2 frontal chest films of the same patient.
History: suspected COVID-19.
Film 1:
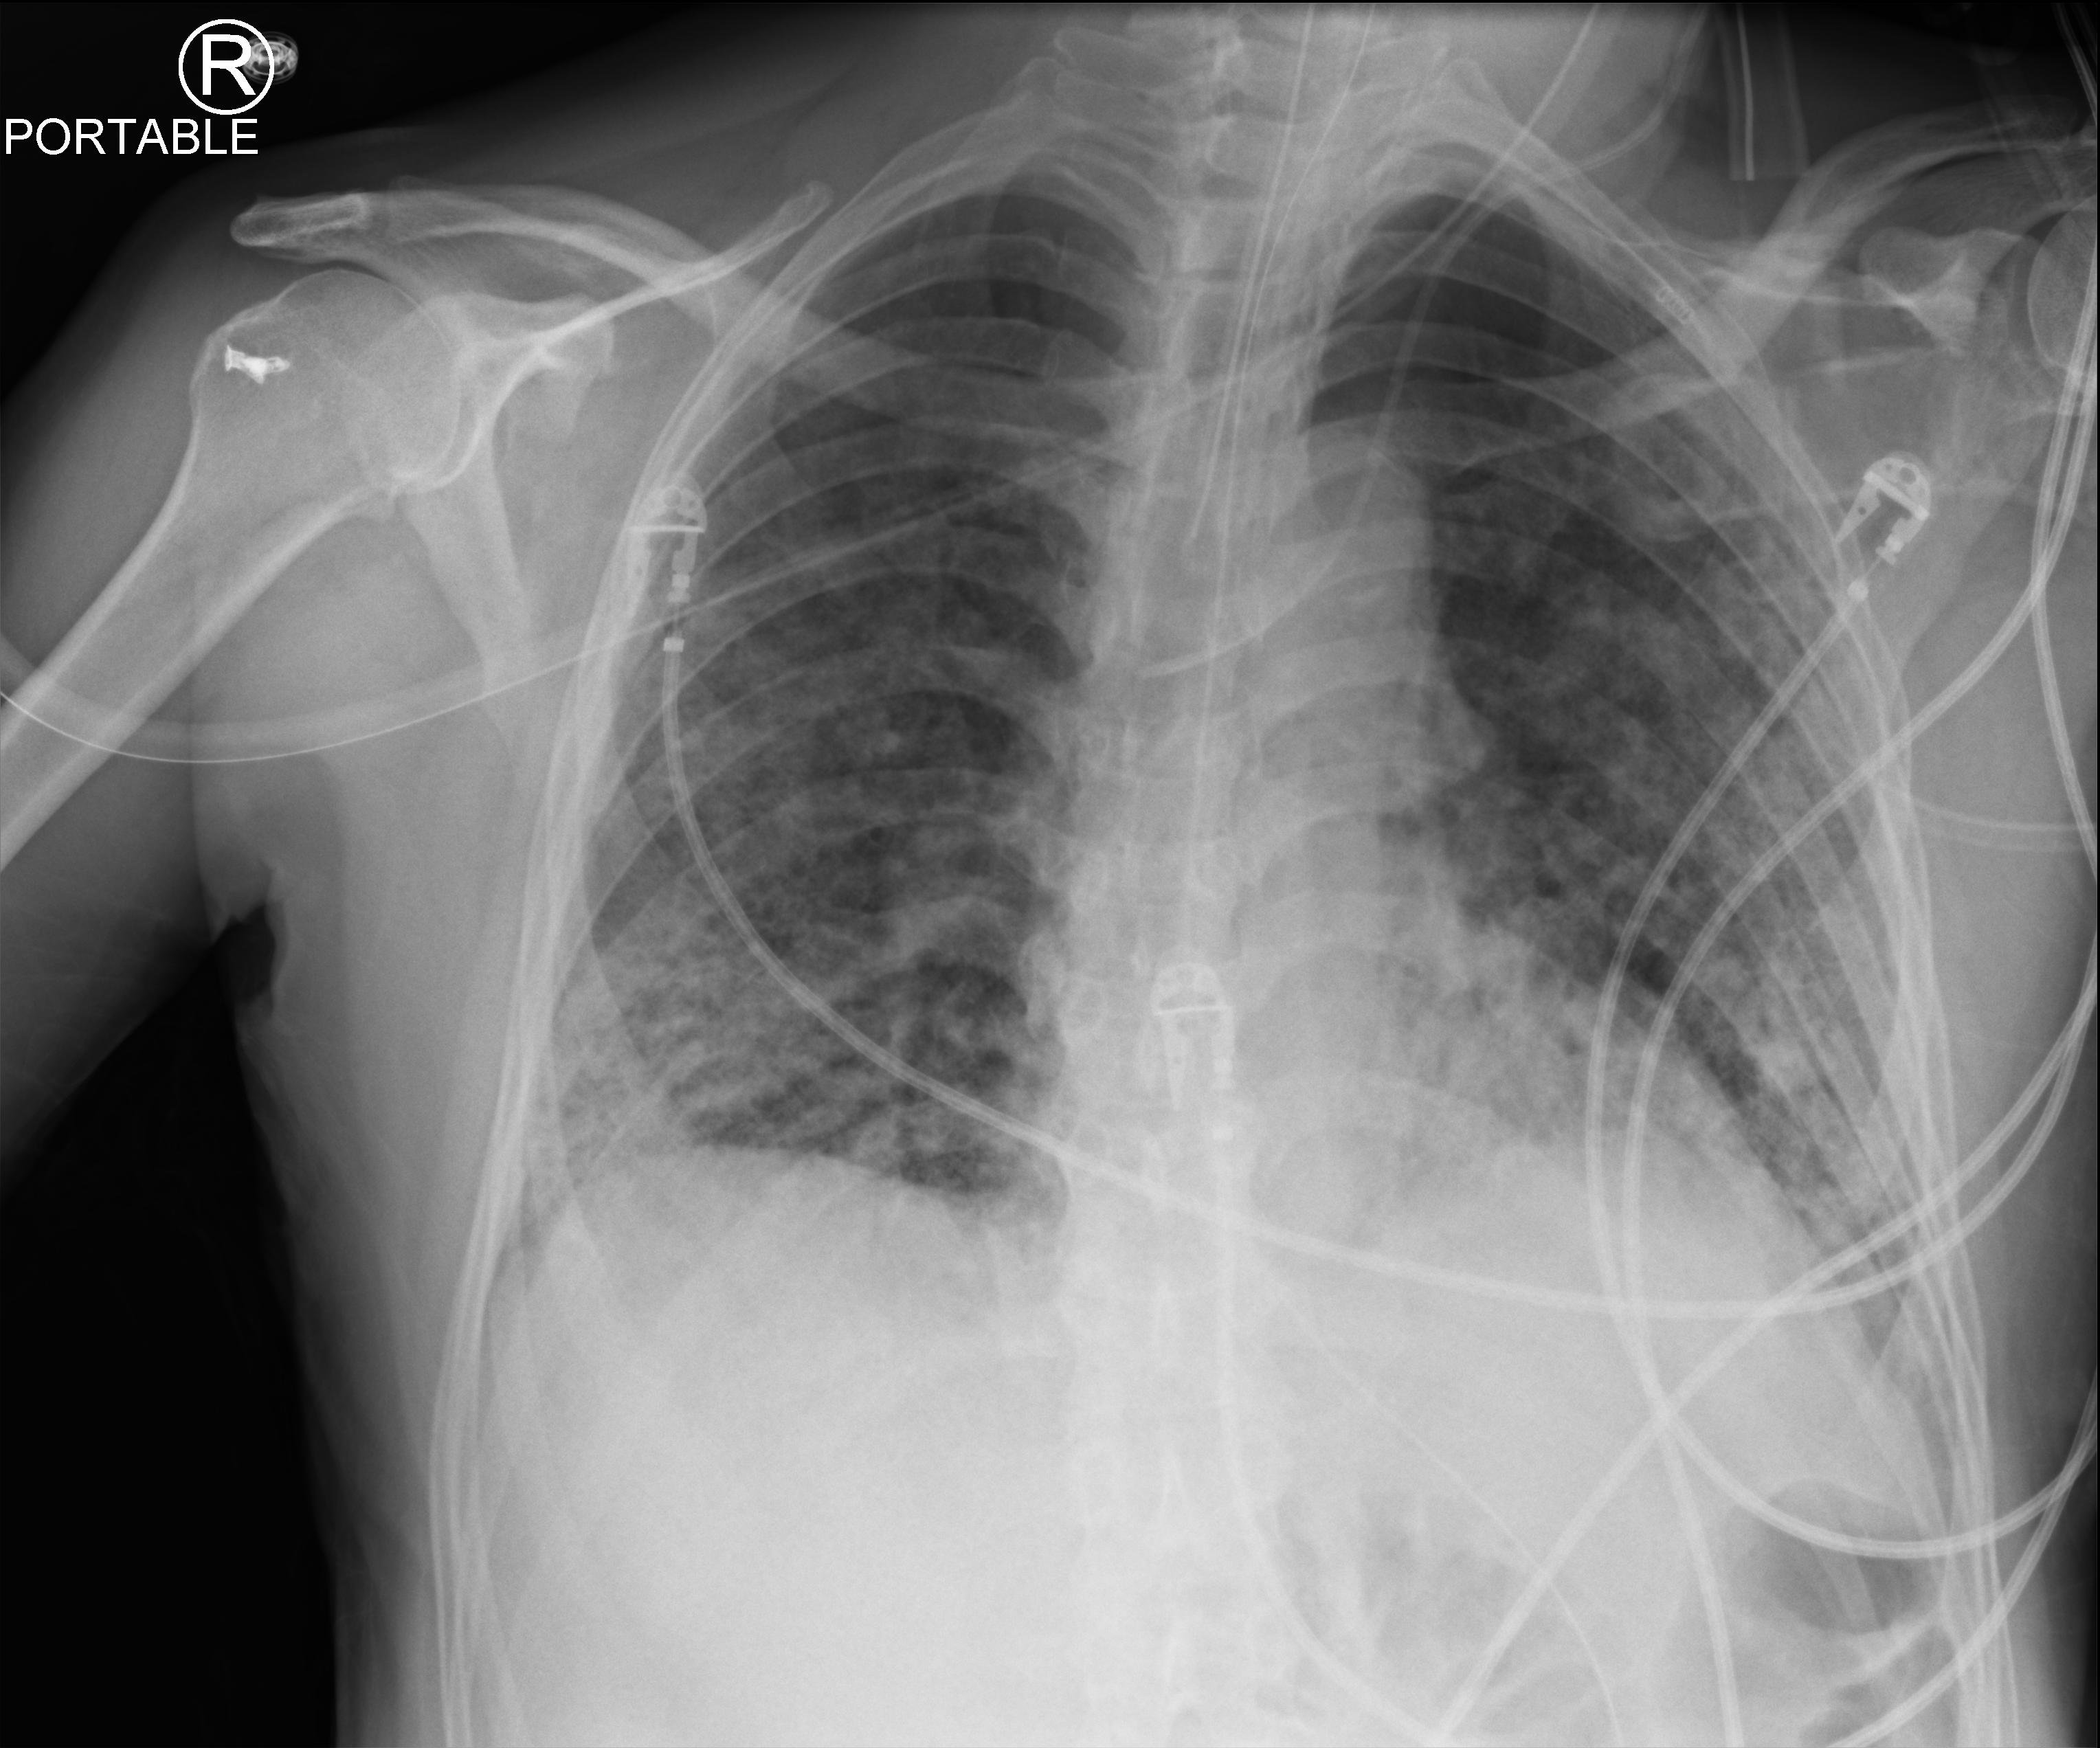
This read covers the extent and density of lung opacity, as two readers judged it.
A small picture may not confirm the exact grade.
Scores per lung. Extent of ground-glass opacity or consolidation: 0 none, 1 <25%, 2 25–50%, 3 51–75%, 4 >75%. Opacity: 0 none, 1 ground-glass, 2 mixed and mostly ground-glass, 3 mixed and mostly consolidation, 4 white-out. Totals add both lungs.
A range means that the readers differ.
Right lung extent 3, opacity 2–3; left lung extent 3, opacity 2–3. Mean totals: extent 6 of 8, opacity 5 of 8.
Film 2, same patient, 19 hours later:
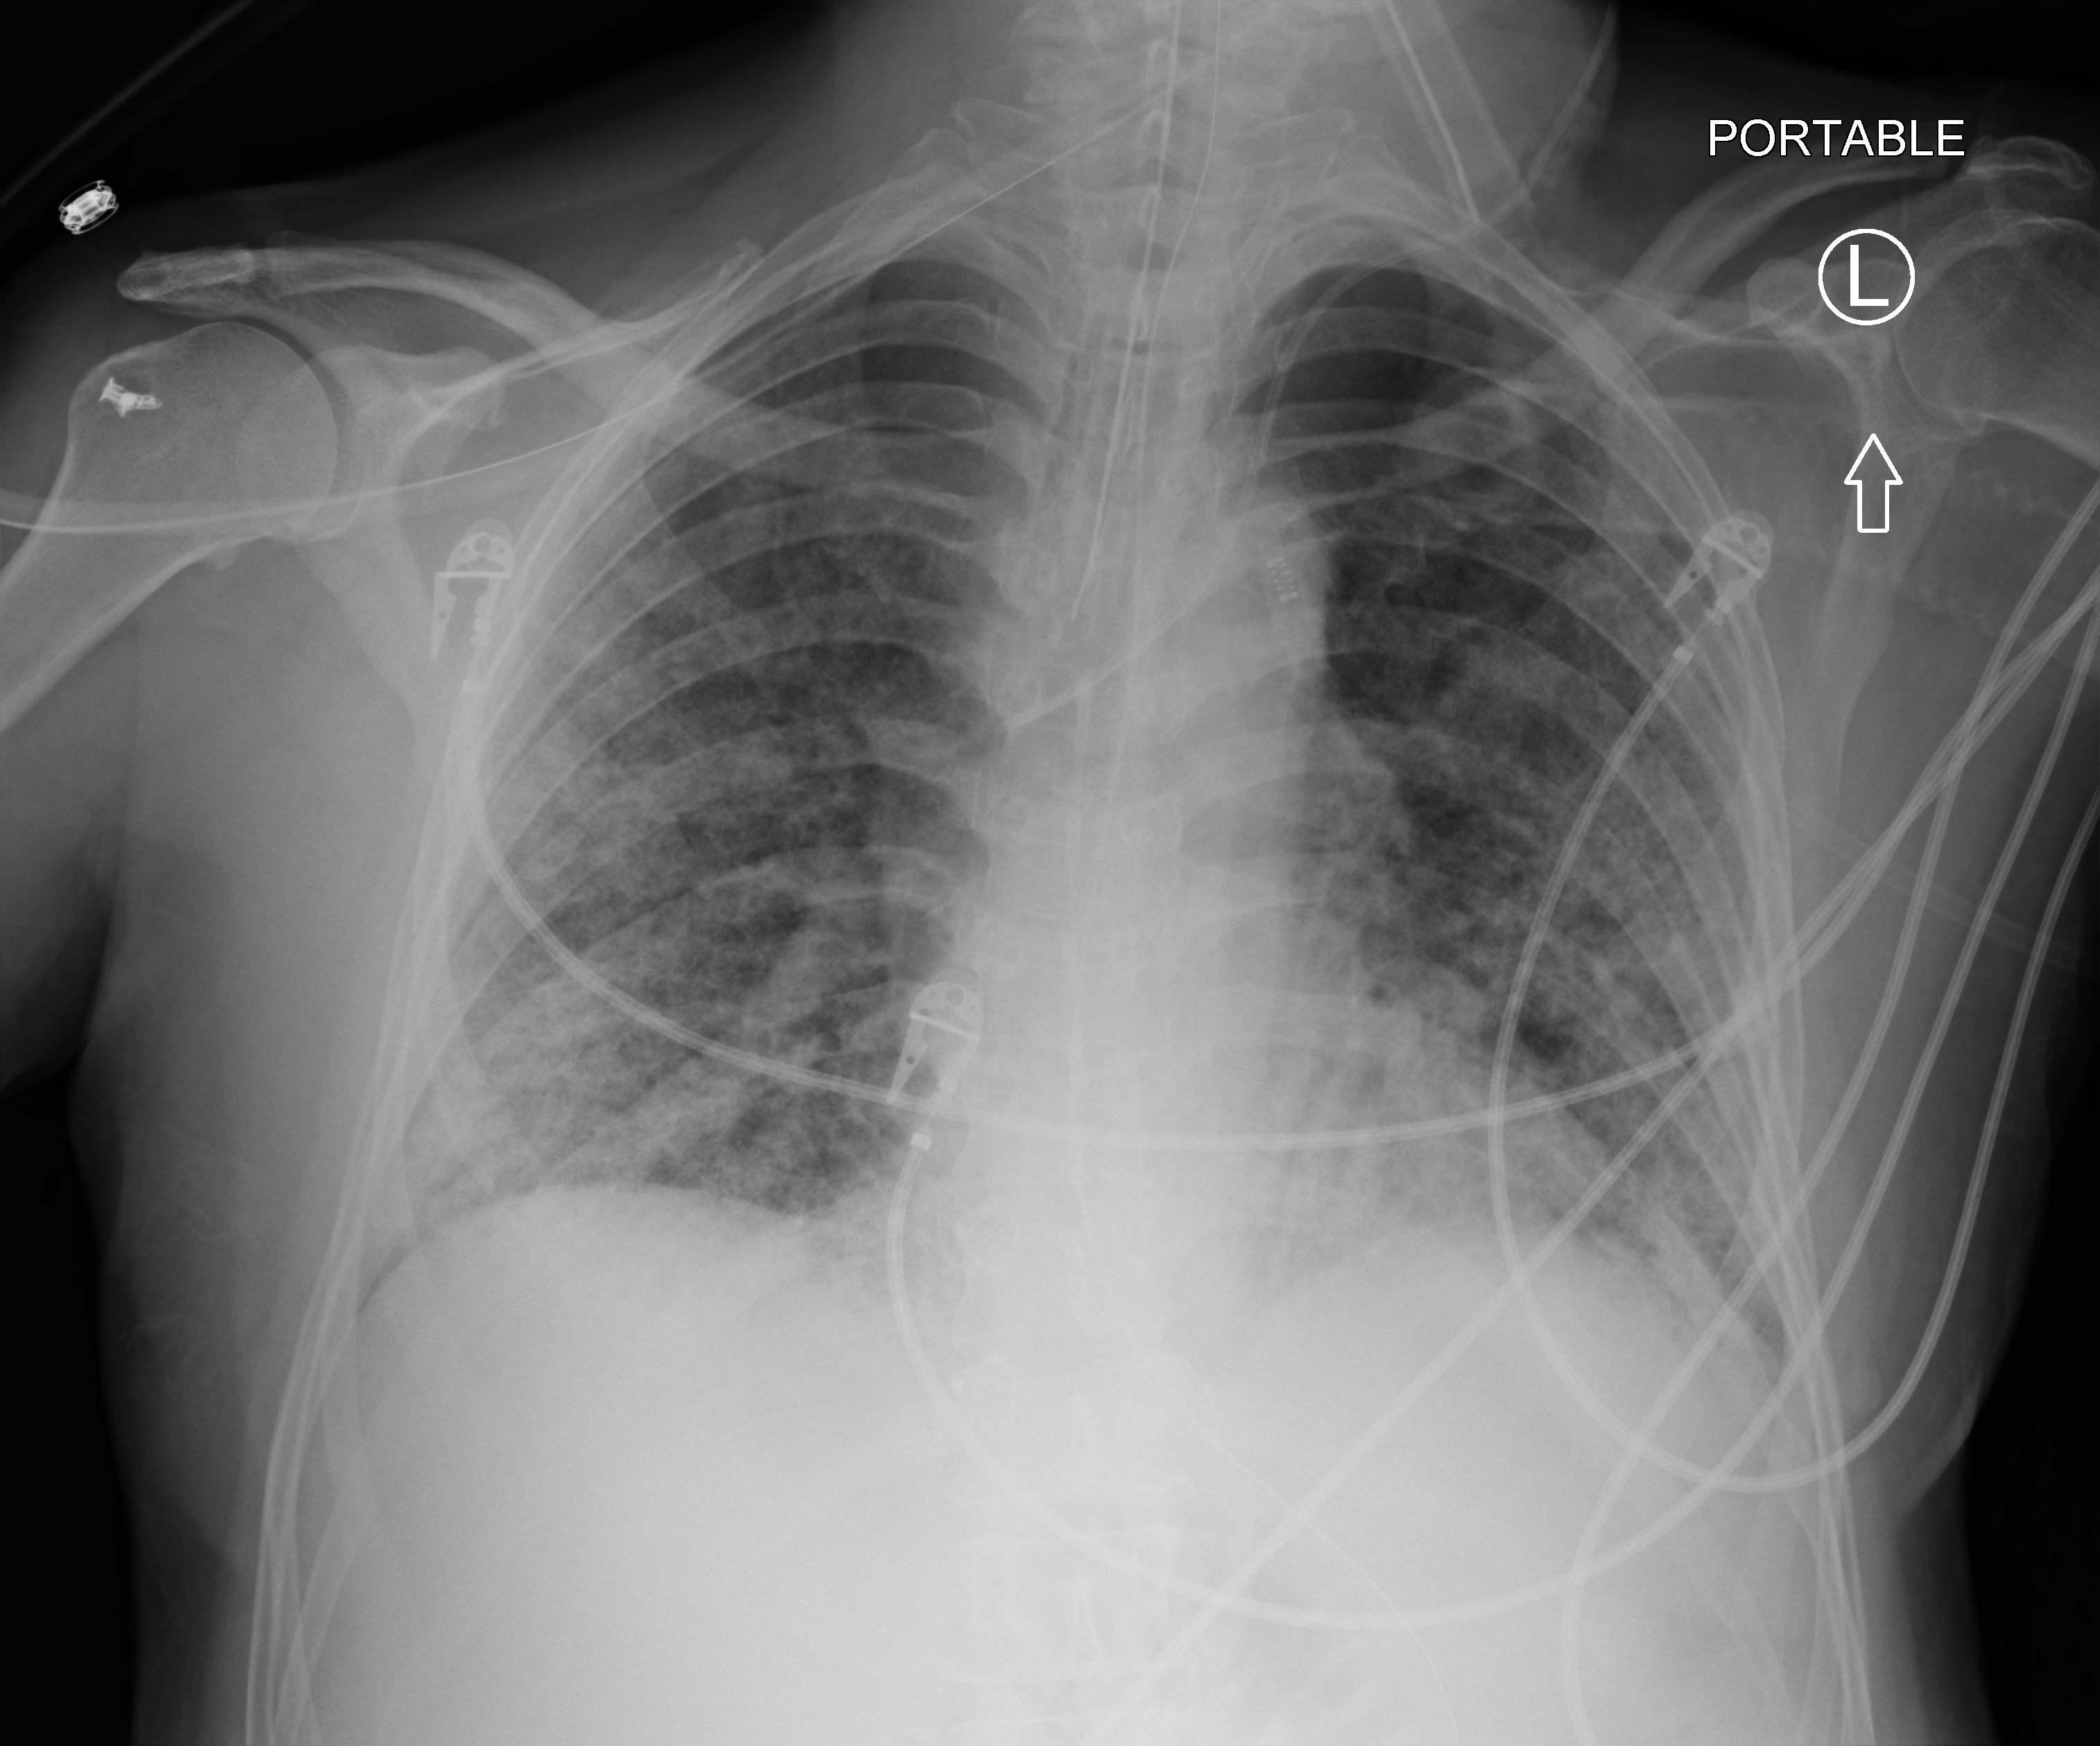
Right lung extent 3–4, opacity 2–3; left lung extent 3–4, opacity 2–3. Mean totals: extent 7 of 8, opacity 5 of 8.
From the first film to the last, mean total extent rose from 6 to 7 of 8.